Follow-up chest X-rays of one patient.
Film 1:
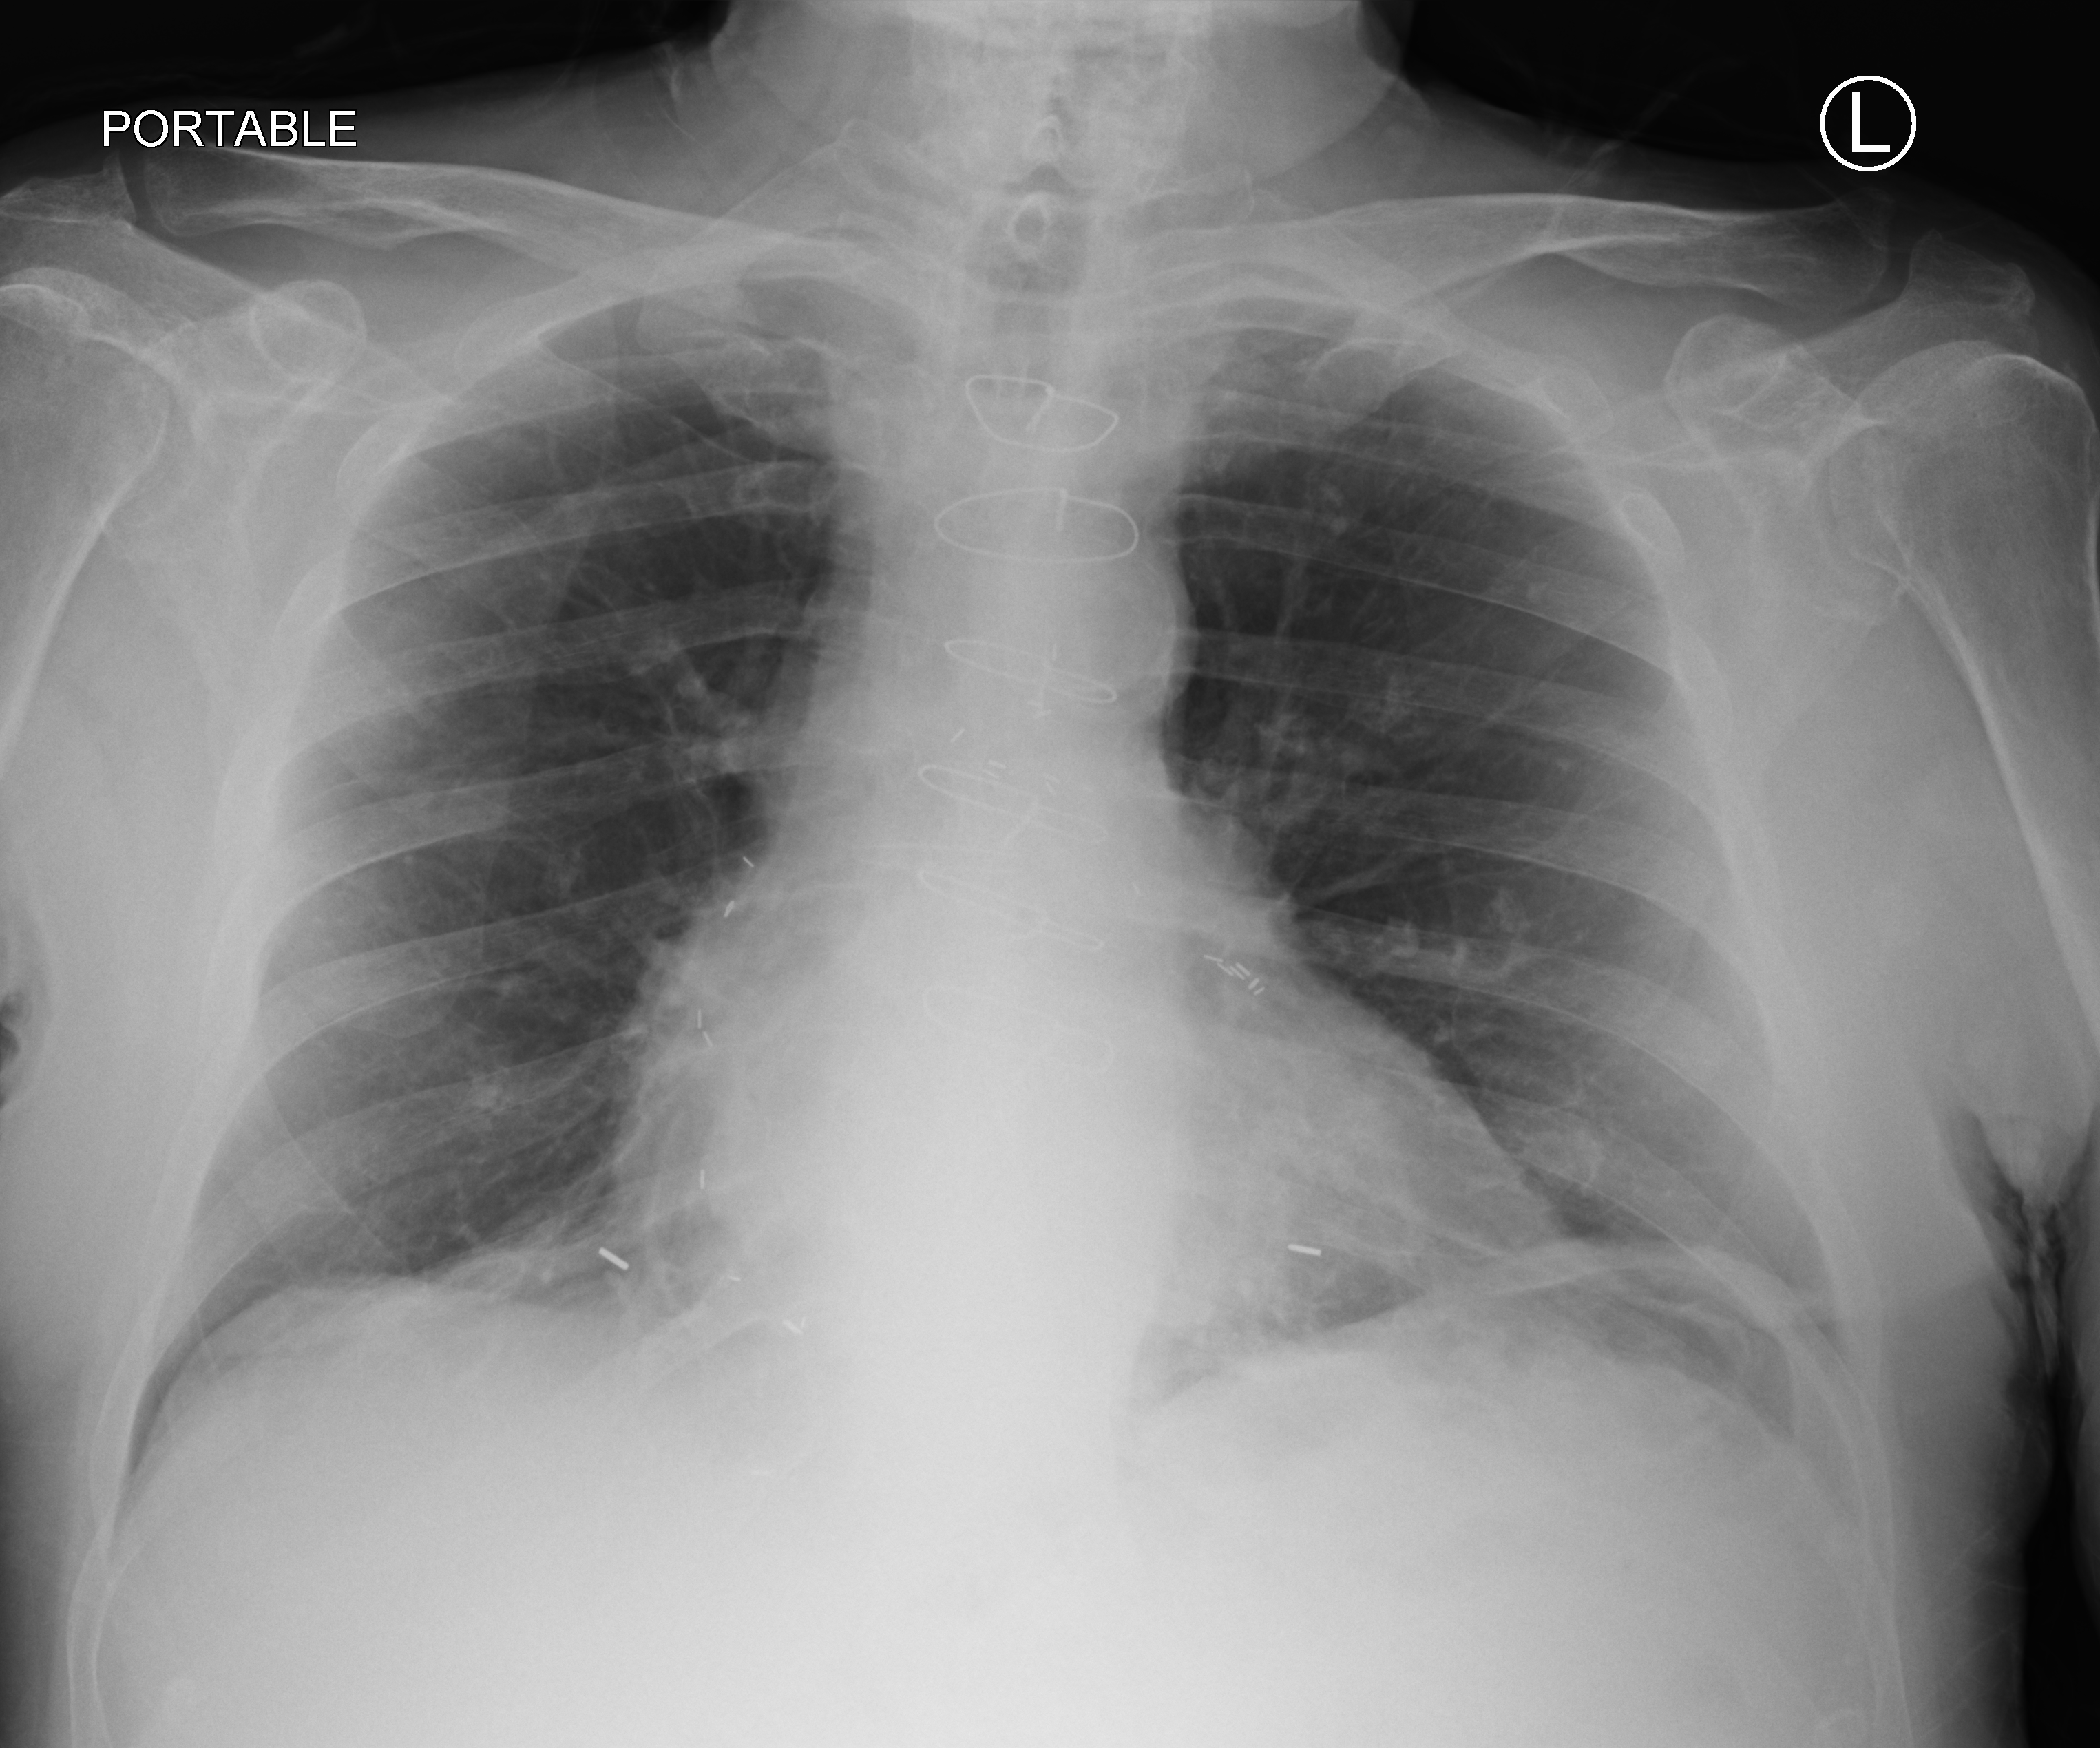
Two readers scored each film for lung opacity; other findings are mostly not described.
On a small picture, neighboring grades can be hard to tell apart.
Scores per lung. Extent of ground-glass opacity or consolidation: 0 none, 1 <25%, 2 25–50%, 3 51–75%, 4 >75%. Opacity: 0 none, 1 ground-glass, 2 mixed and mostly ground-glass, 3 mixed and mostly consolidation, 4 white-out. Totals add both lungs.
{"reads": [{"right_extent": 0, "right_opacity": 0, "left_extent": 0, "left_opacity": 0}, {"right_extent": 0, "right_opacity": 0, "left_extent": 0, "left_opacity": 0}]}
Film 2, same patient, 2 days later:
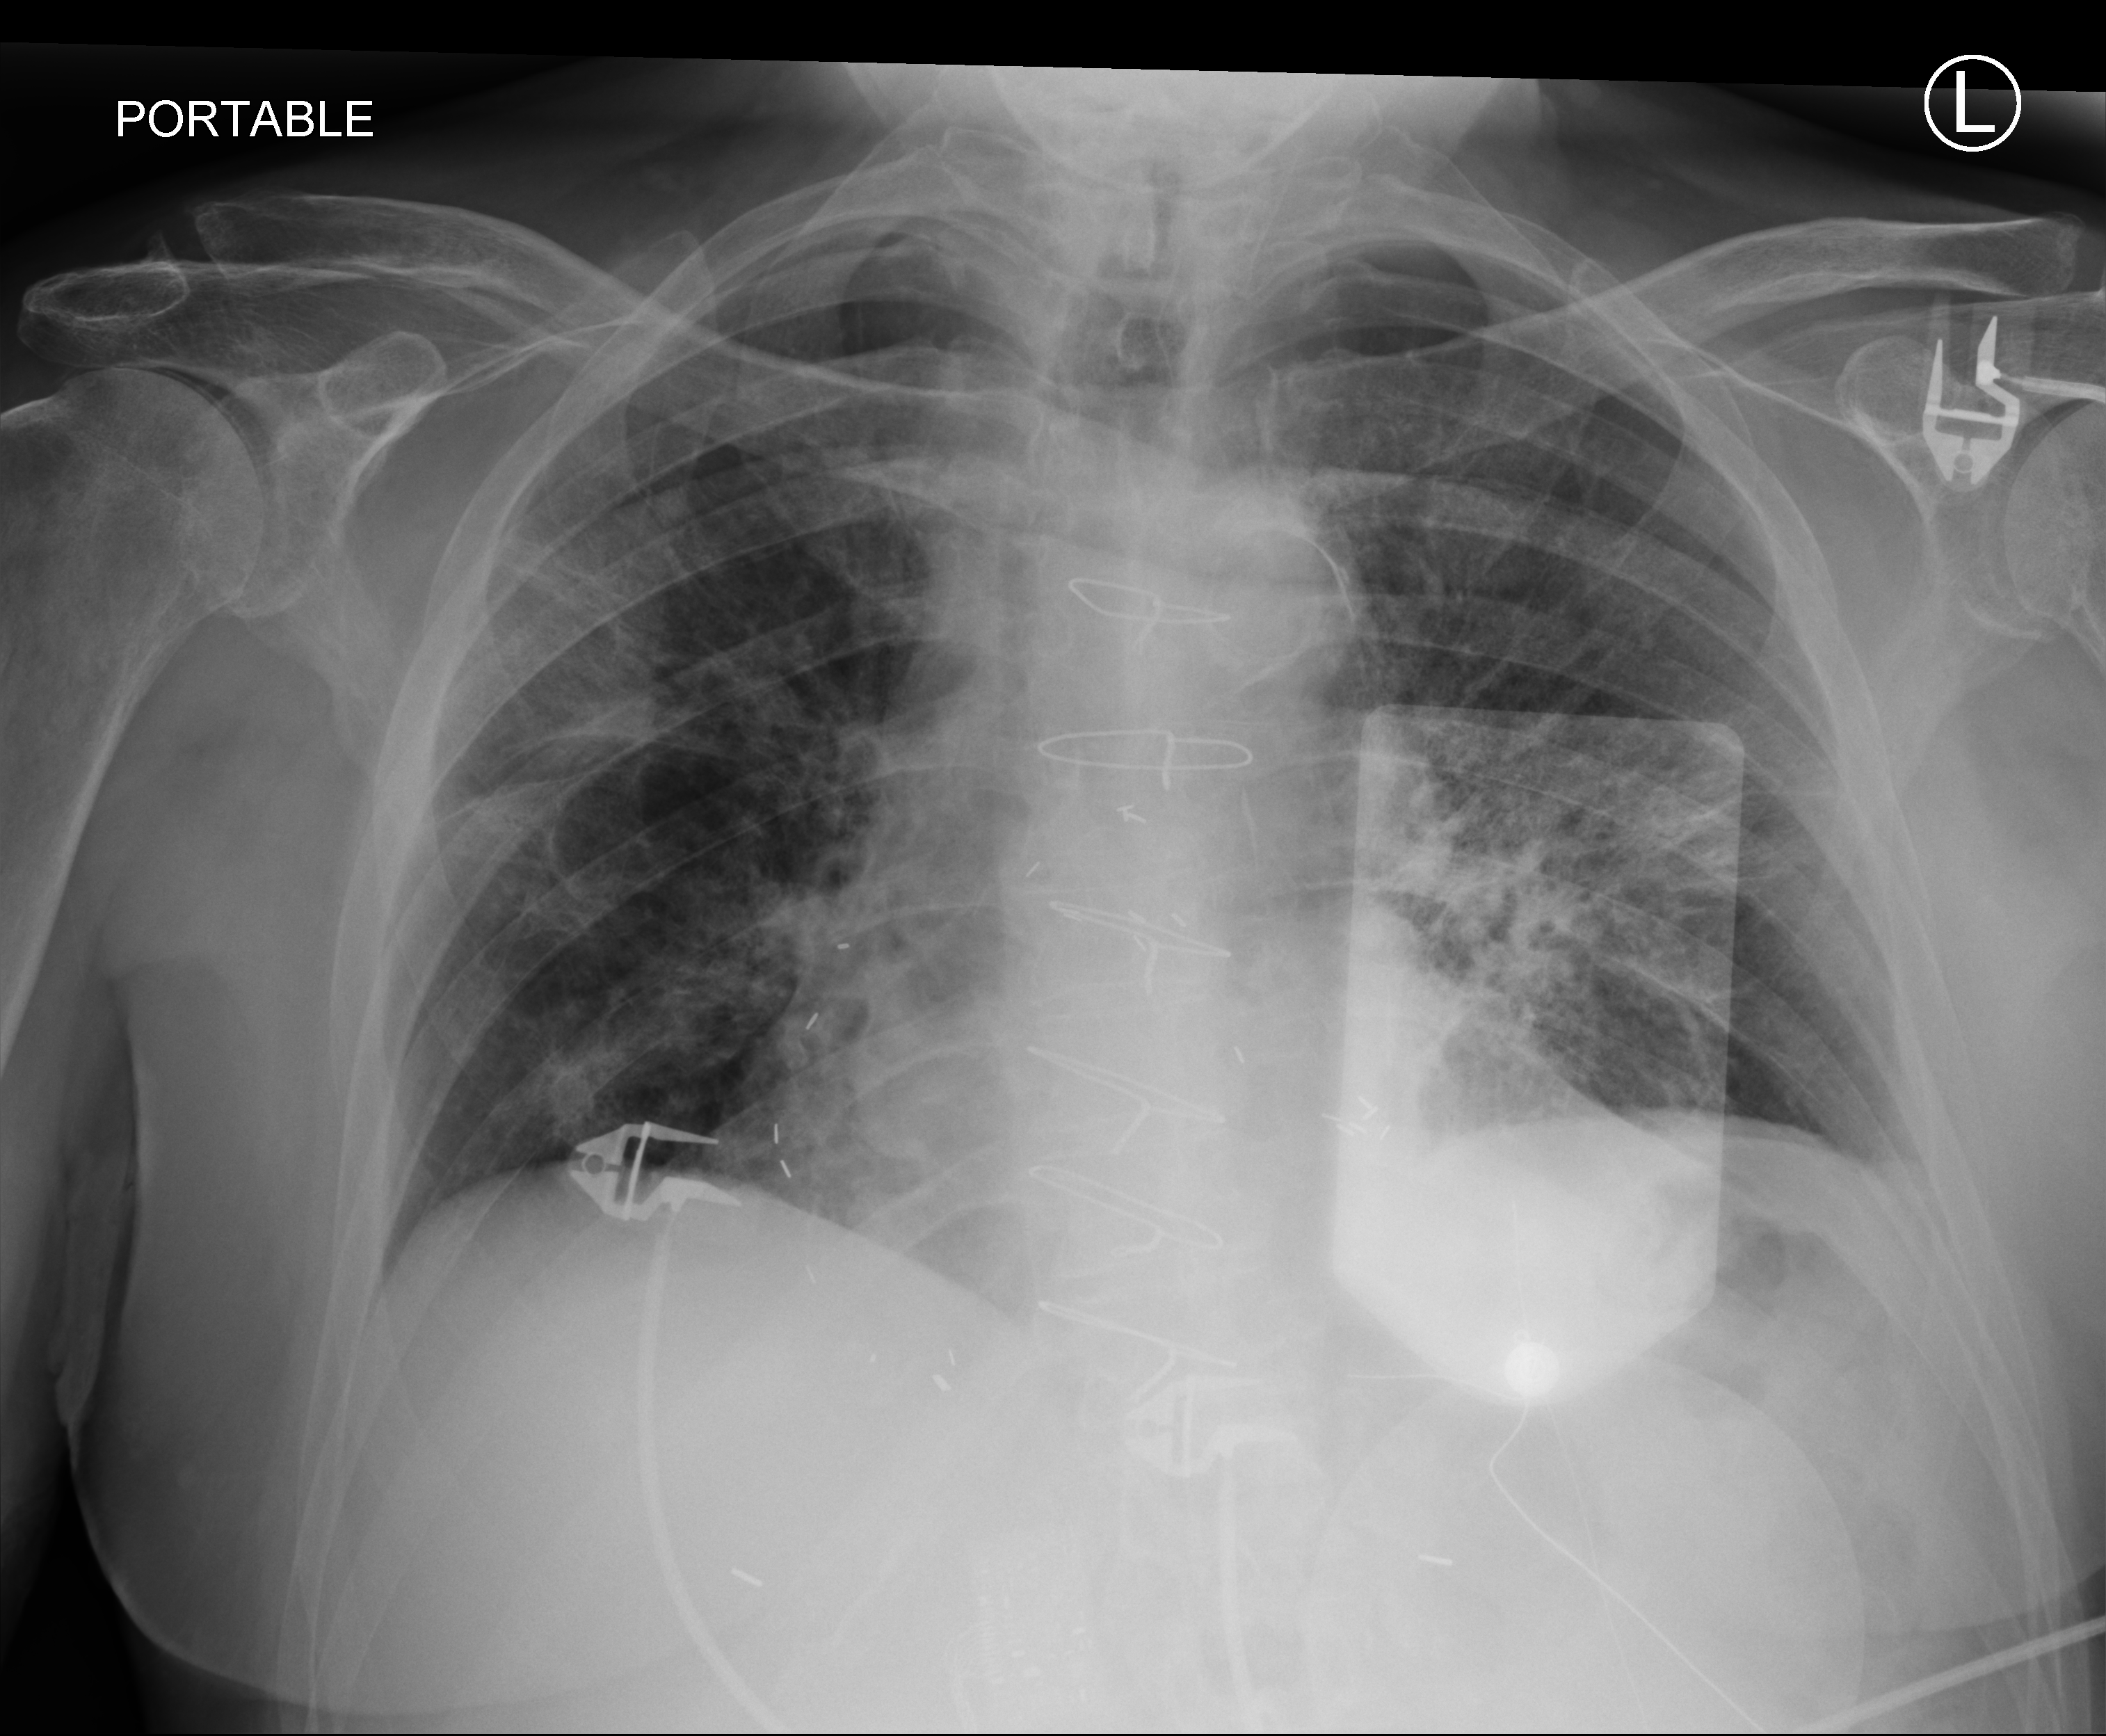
{"reads": [{"right_extent": 2, "right_opacity": 1, "left_extent": 2, "left_opacity": 1}, {"right_extent": 2, "right_opacity": 2, "left_extent": 2, "left_opacity": 2}]}
Mean total extent rose from 0 of 8 on the first film to 4 on the last.